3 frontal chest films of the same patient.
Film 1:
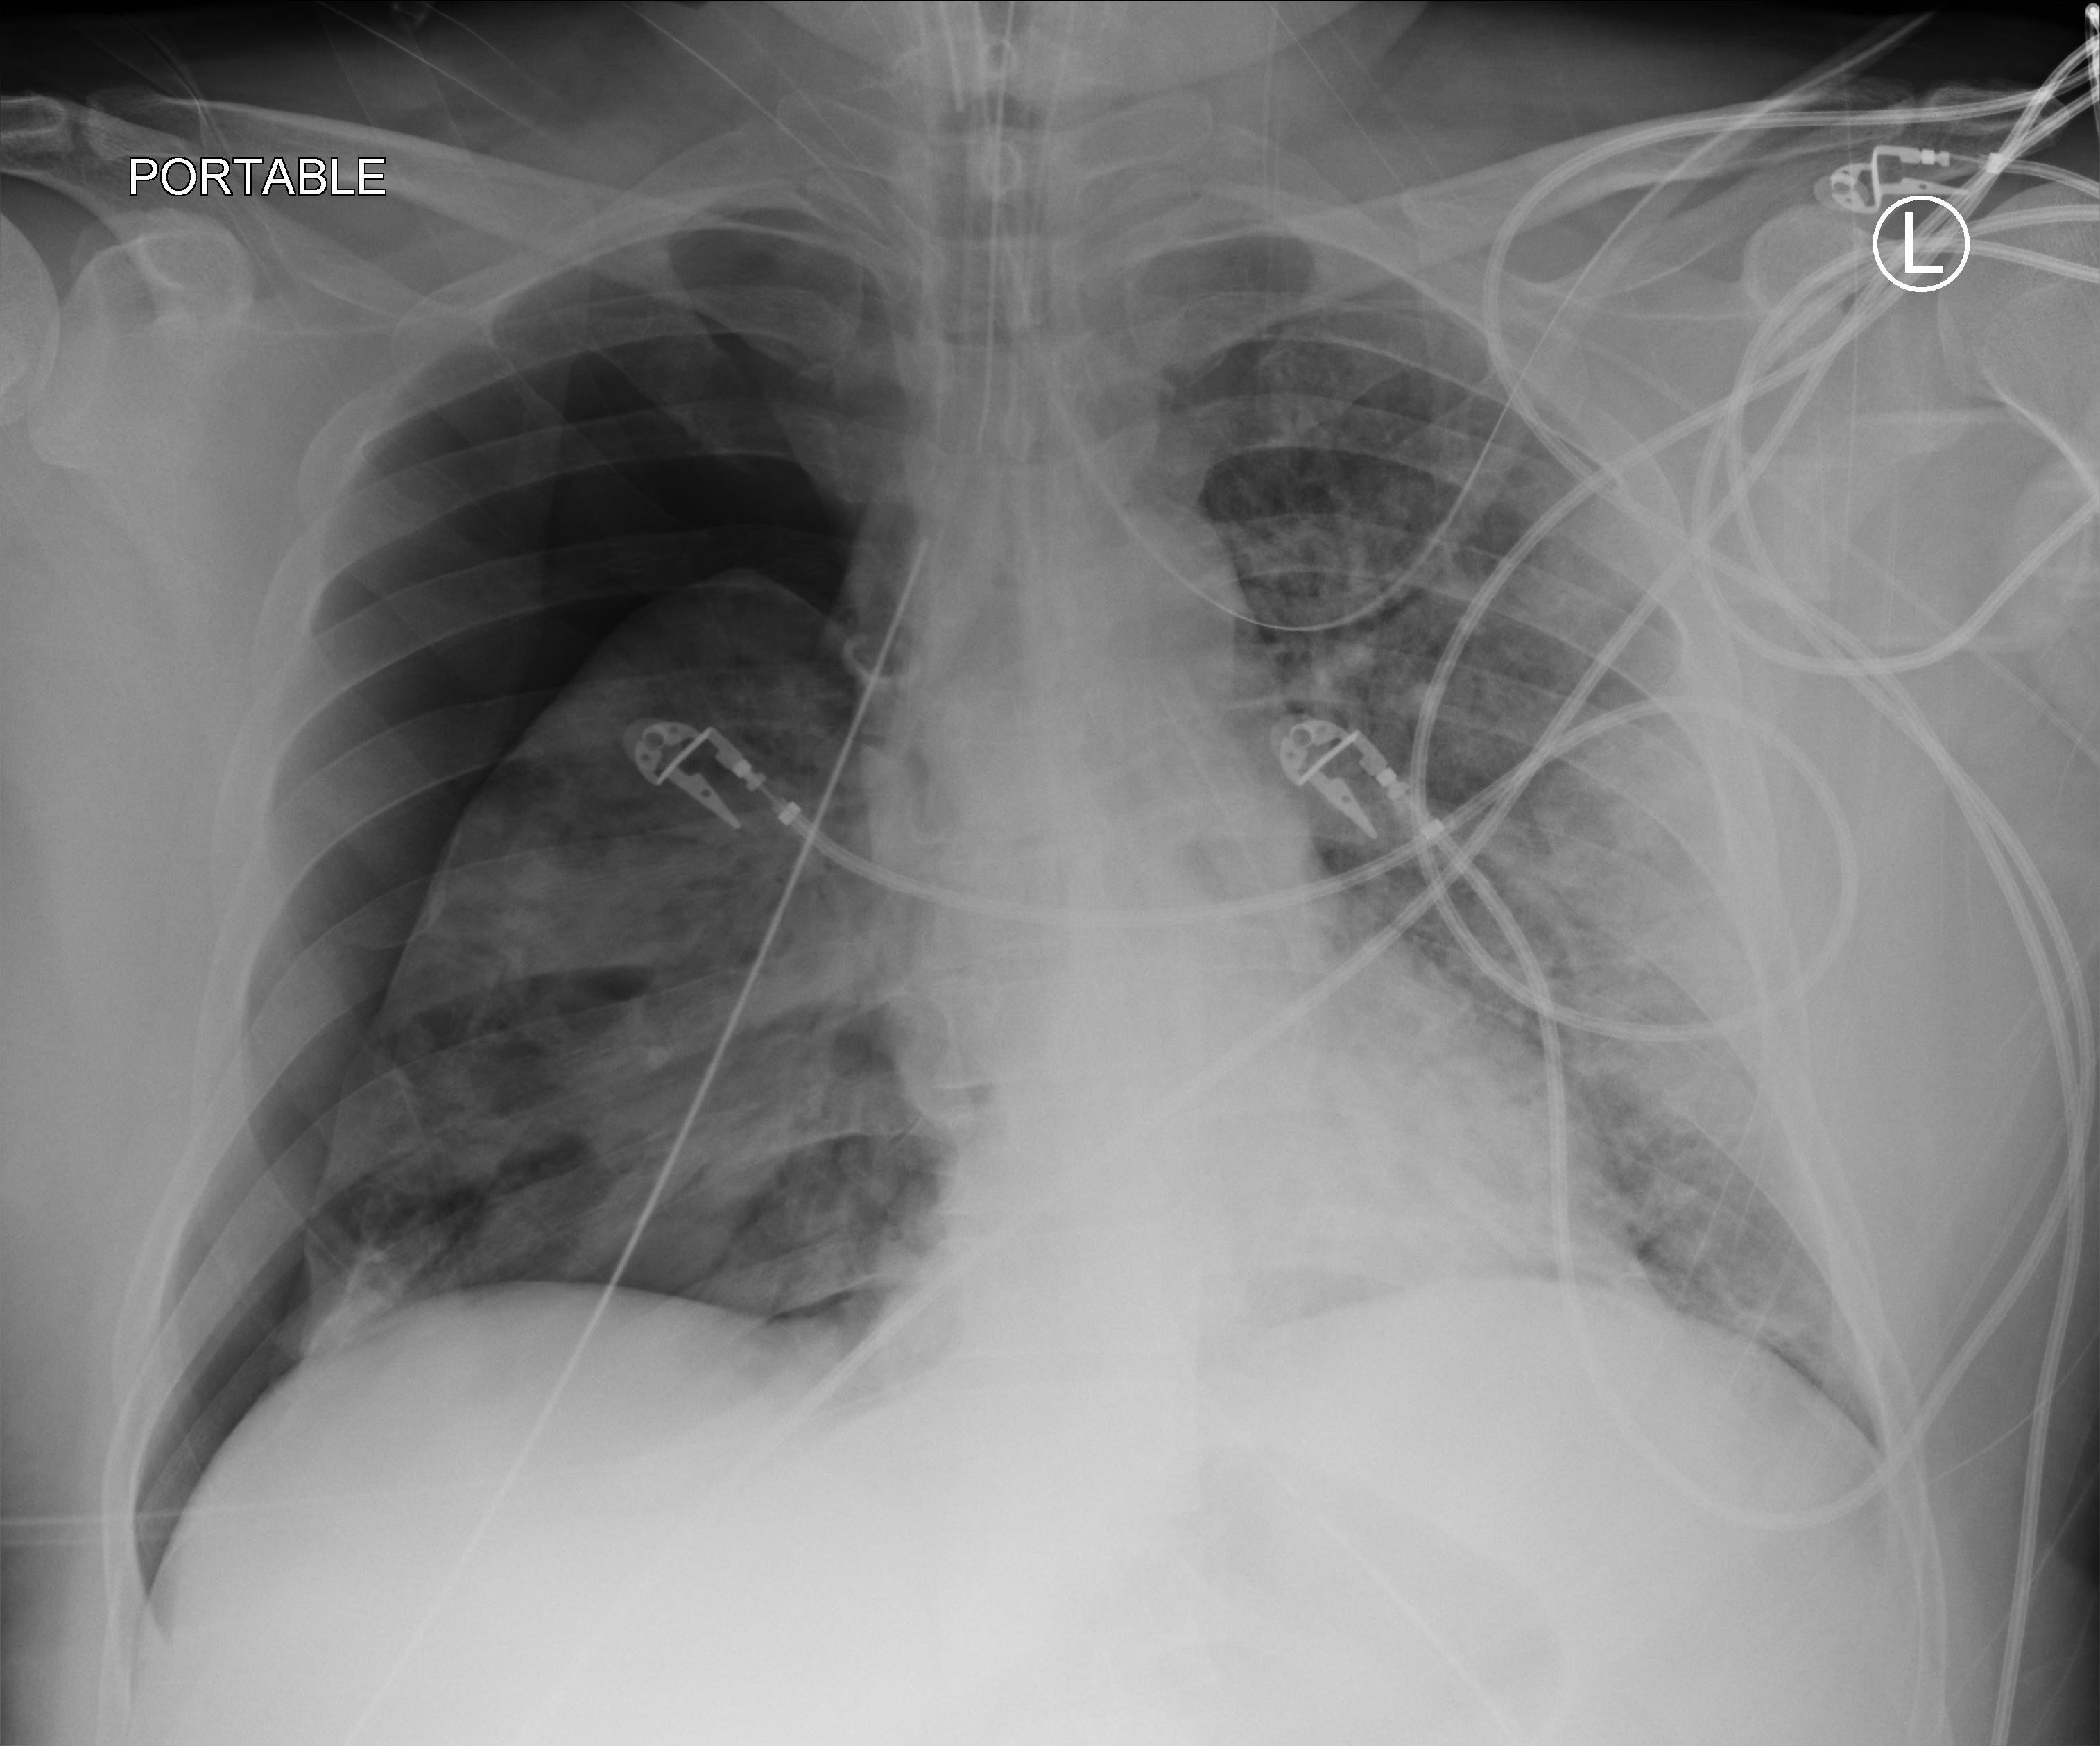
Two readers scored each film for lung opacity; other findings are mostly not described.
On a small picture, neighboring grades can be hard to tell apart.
Right lung: mixed opacity, mostly consolidation, involving over 75%. Left lung: mixed opacity, mostly consolidation, involving 51–100% (readers differ).
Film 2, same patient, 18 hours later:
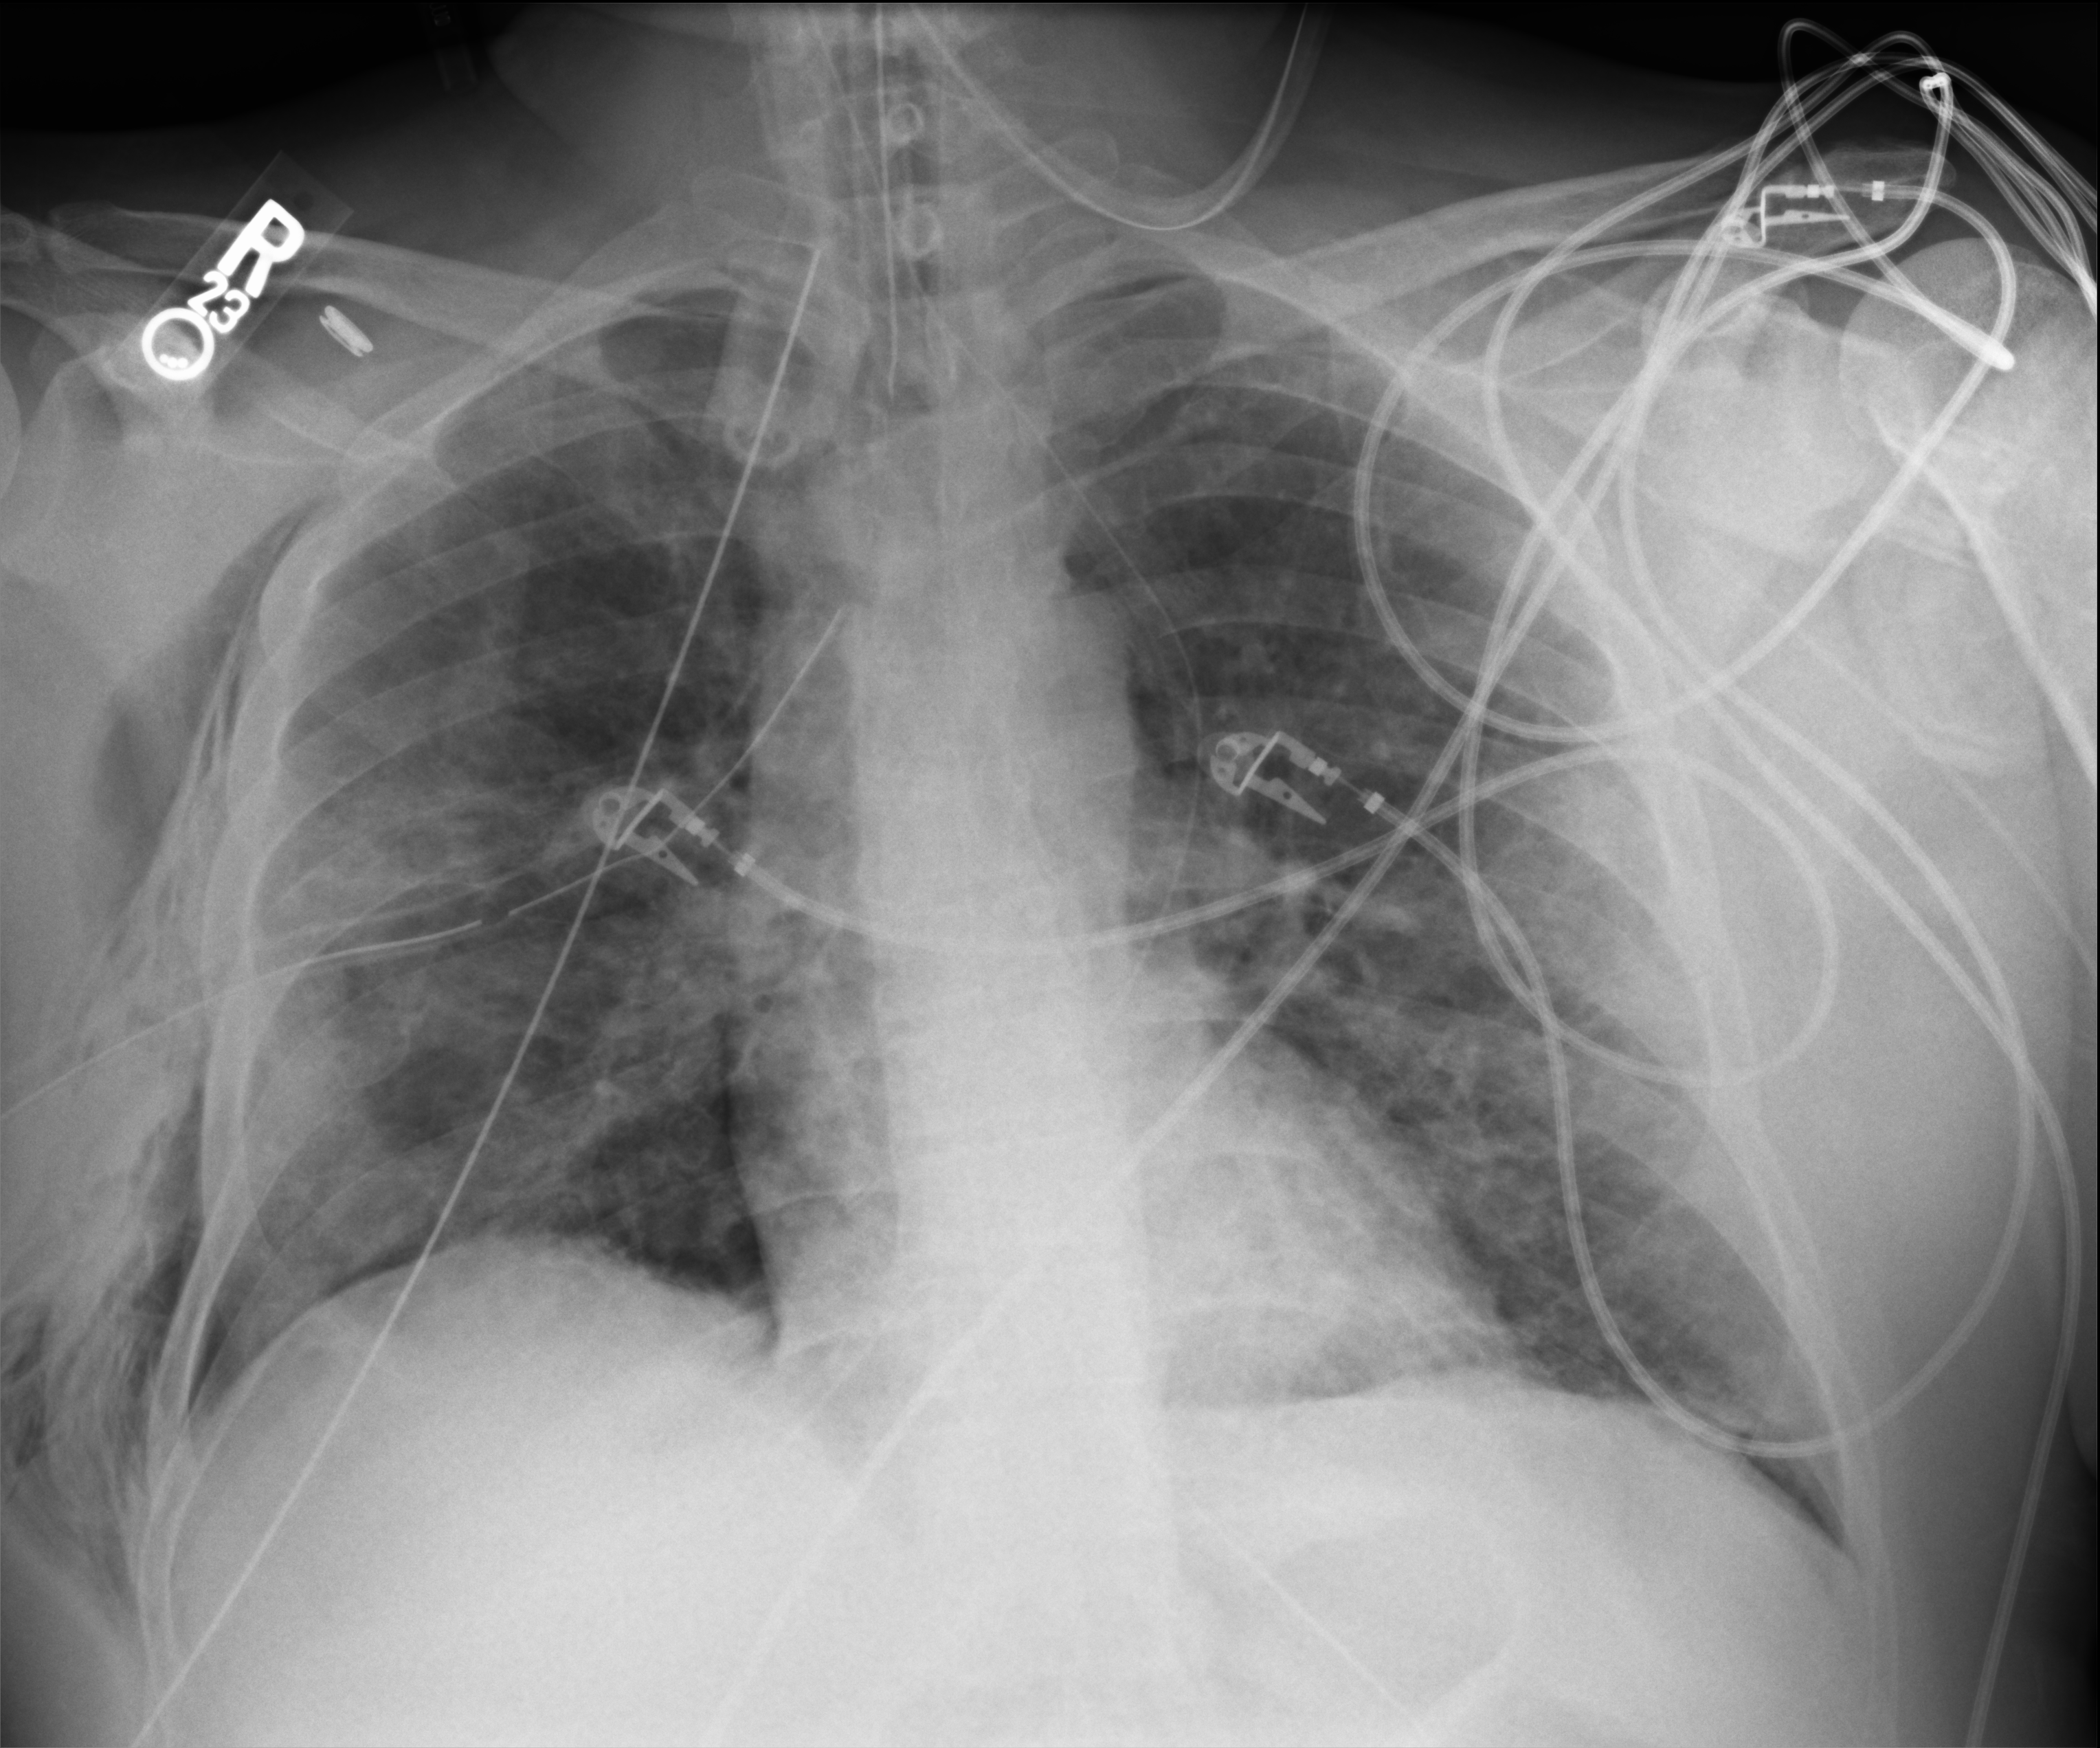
Right lung: one reader saw mixed opacity, mostly consolidation, involving 51–75%; the other saw mixed opacity, mostly ground-glass, involving 51–75%. Left lung: one reader saw mixed opacity, mostly consolidation, involving 51–75%; the other saw mixed opacity, mostly ground-glass, involving 51–75%.
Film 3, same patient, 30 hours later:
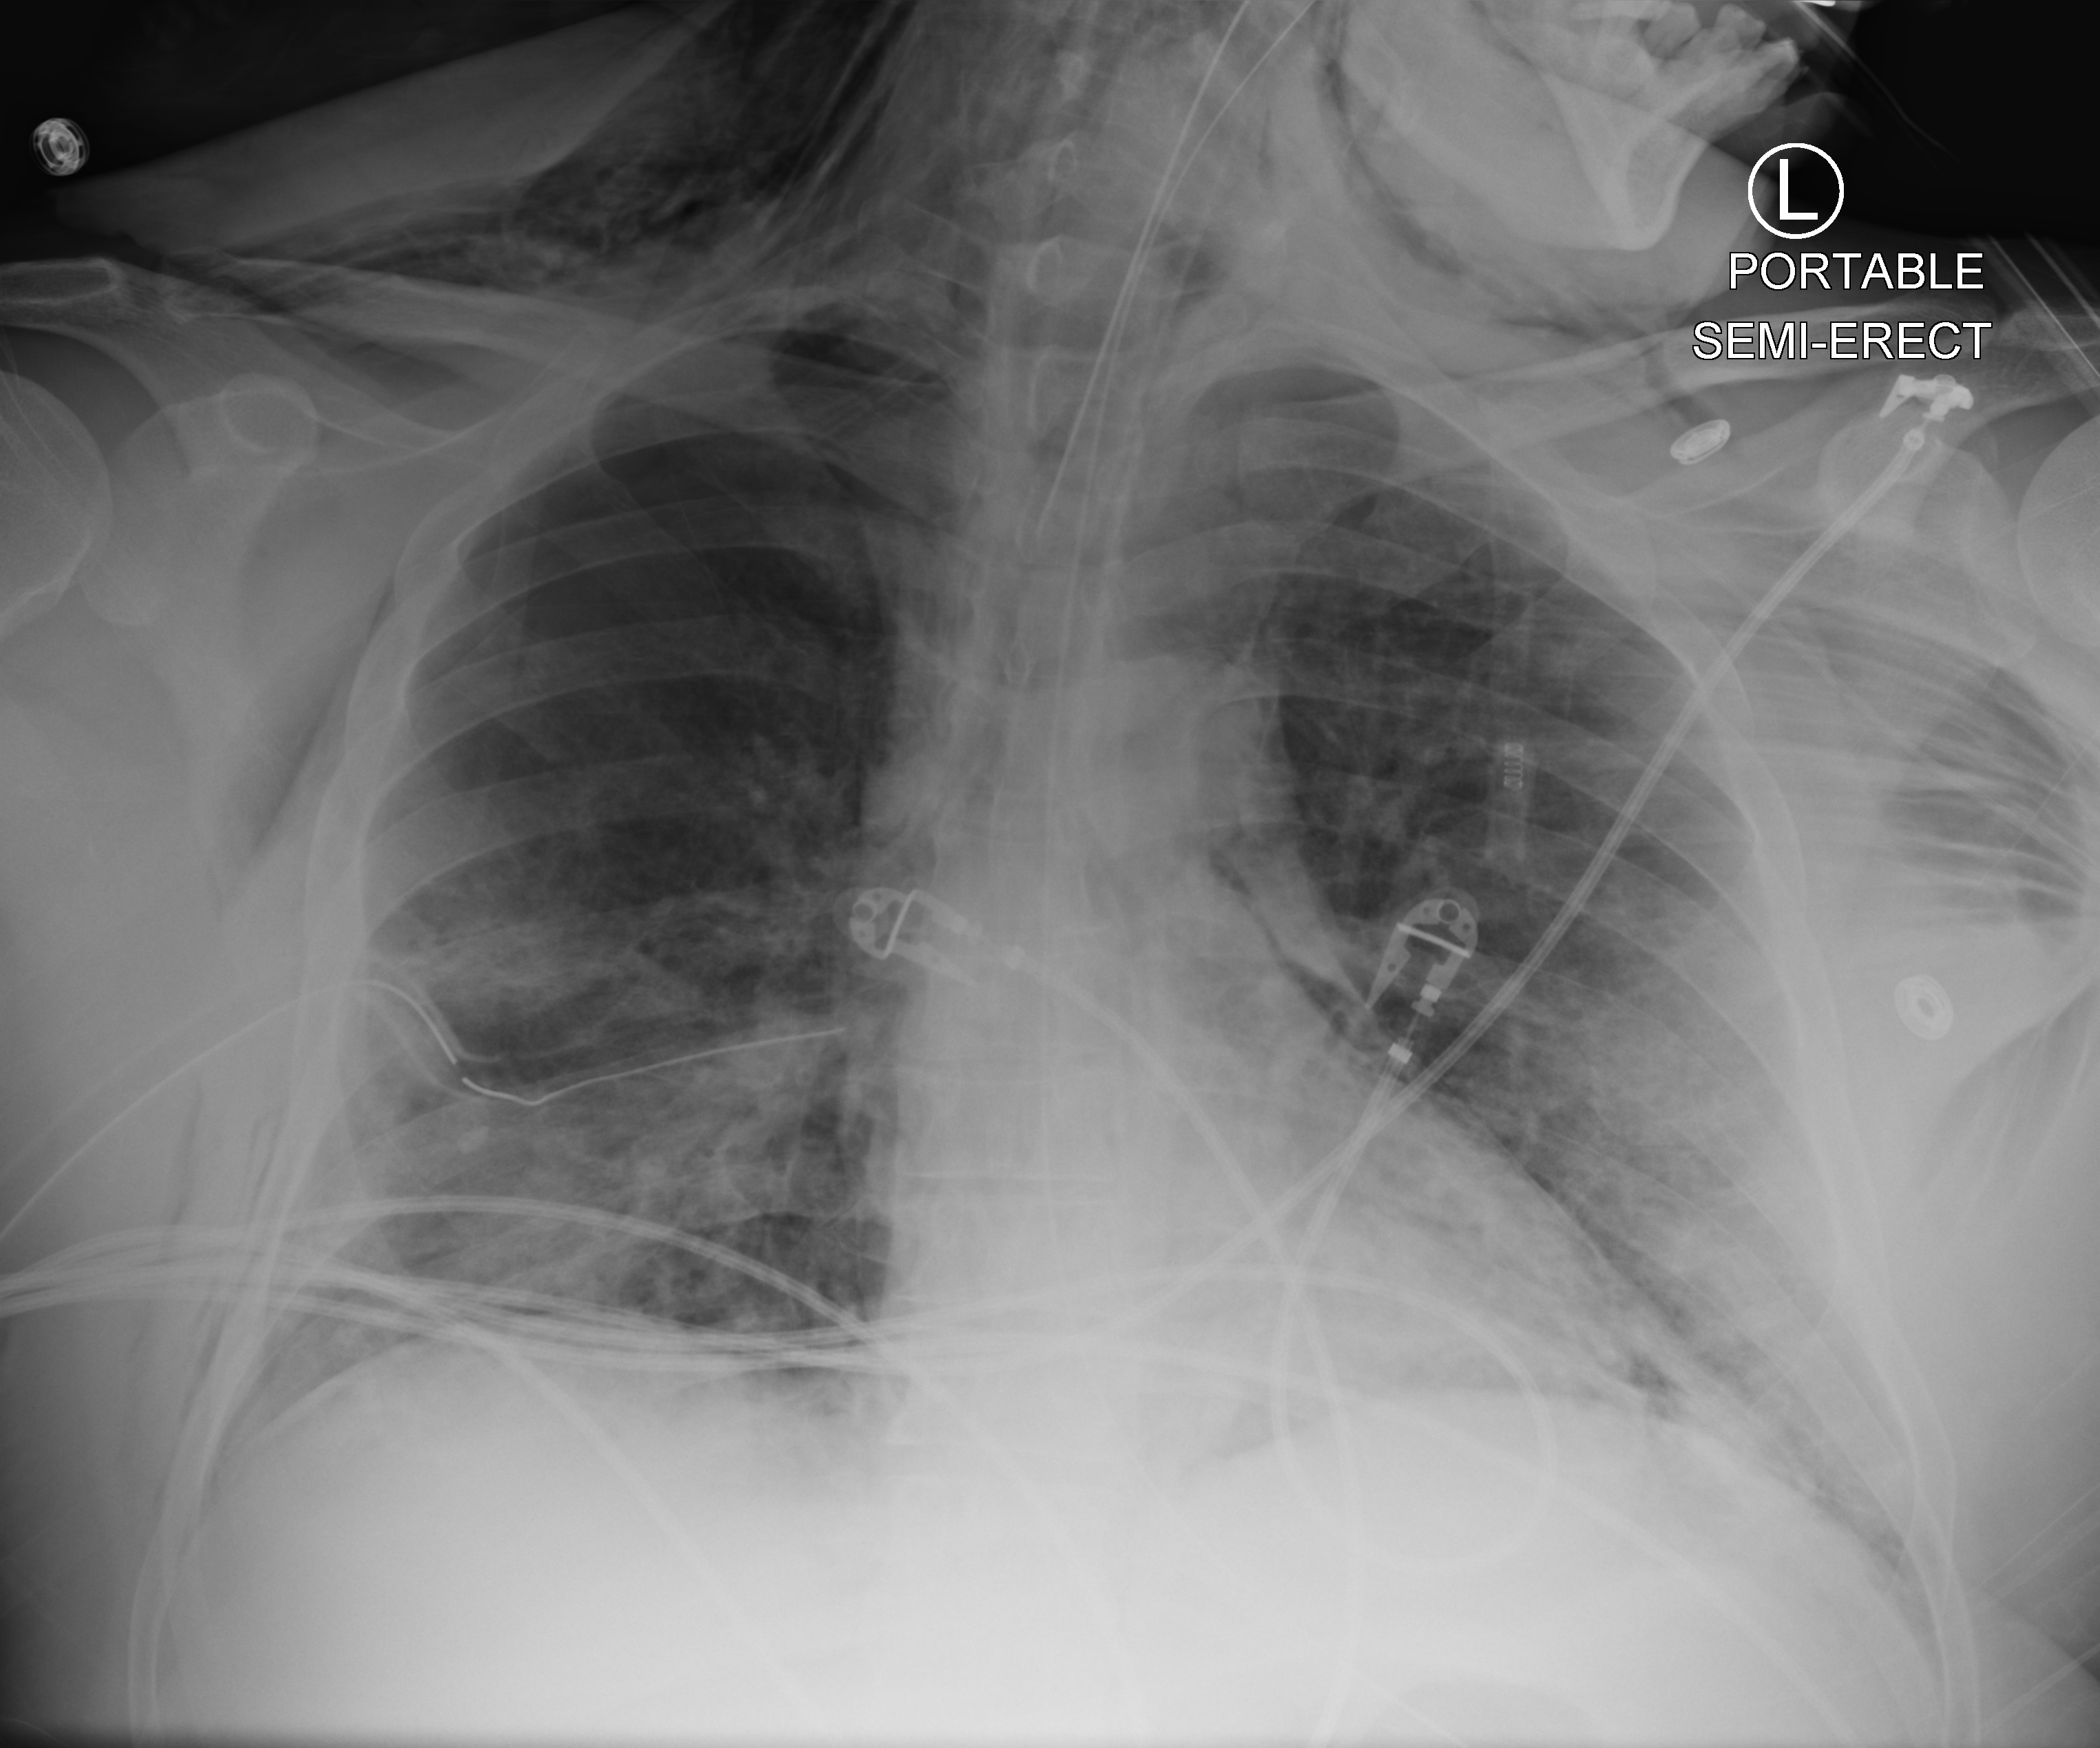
Right lung: one reader saw mixed opacity, mostly consolidation, involving 25–50%; the other saw mixed opacity, mostly ground-glass, involving 25–50%. Left lung: one reader saw mixed opacity, mostly consolidation, involving 25–50%; the other saw mixed opacity, mostly ground-glass, involving 51–75%.
Mean total extent fell from 7.5 of 8 on the first film to 4.5 on the last.